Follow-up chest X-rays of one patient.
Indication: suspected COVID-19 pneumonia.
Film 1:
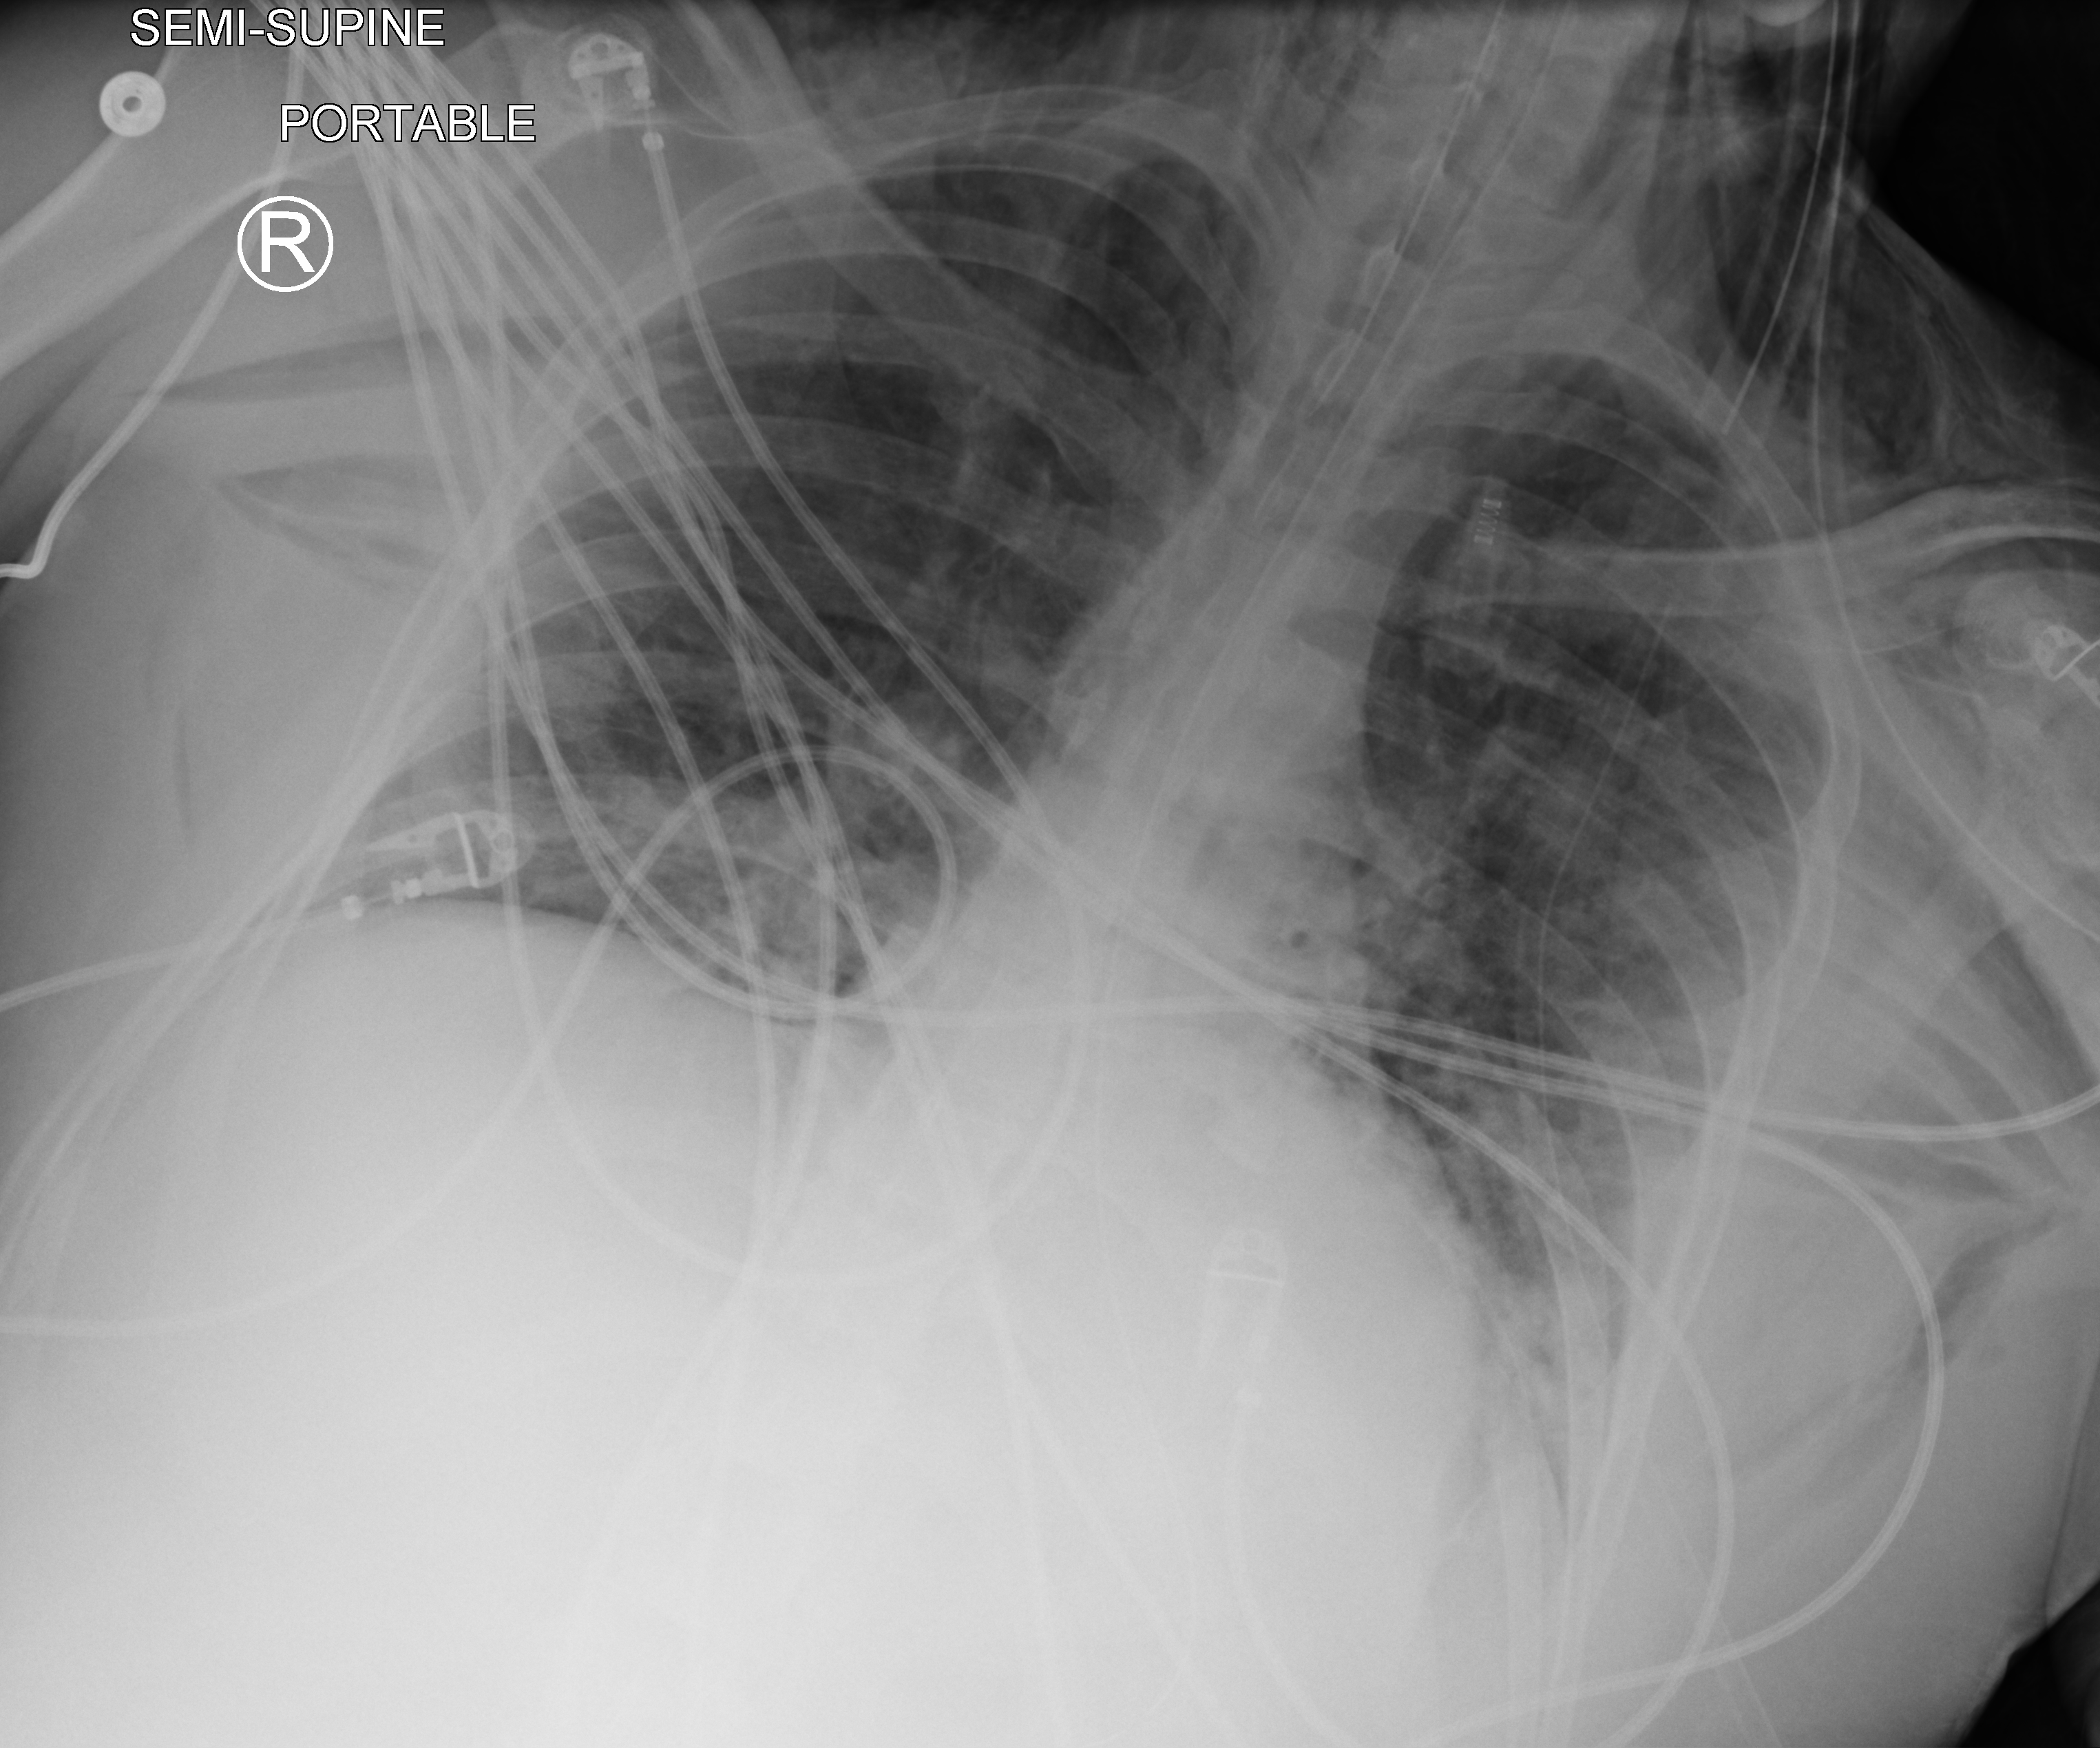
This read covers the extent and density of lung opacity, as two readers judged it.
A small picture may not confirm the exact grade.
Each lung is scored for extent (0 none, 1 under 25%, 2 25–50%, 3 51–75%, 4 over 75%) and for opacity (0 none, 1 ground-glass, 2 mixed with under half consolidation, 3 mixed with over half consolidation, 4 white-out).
Reader 1: extent right 2, left 2 (total 4); opacity right 2, left 2 (total 4).
Reader 2: extent right 1, left 1 (total 2); opacity right 1, left 2 (total 3).
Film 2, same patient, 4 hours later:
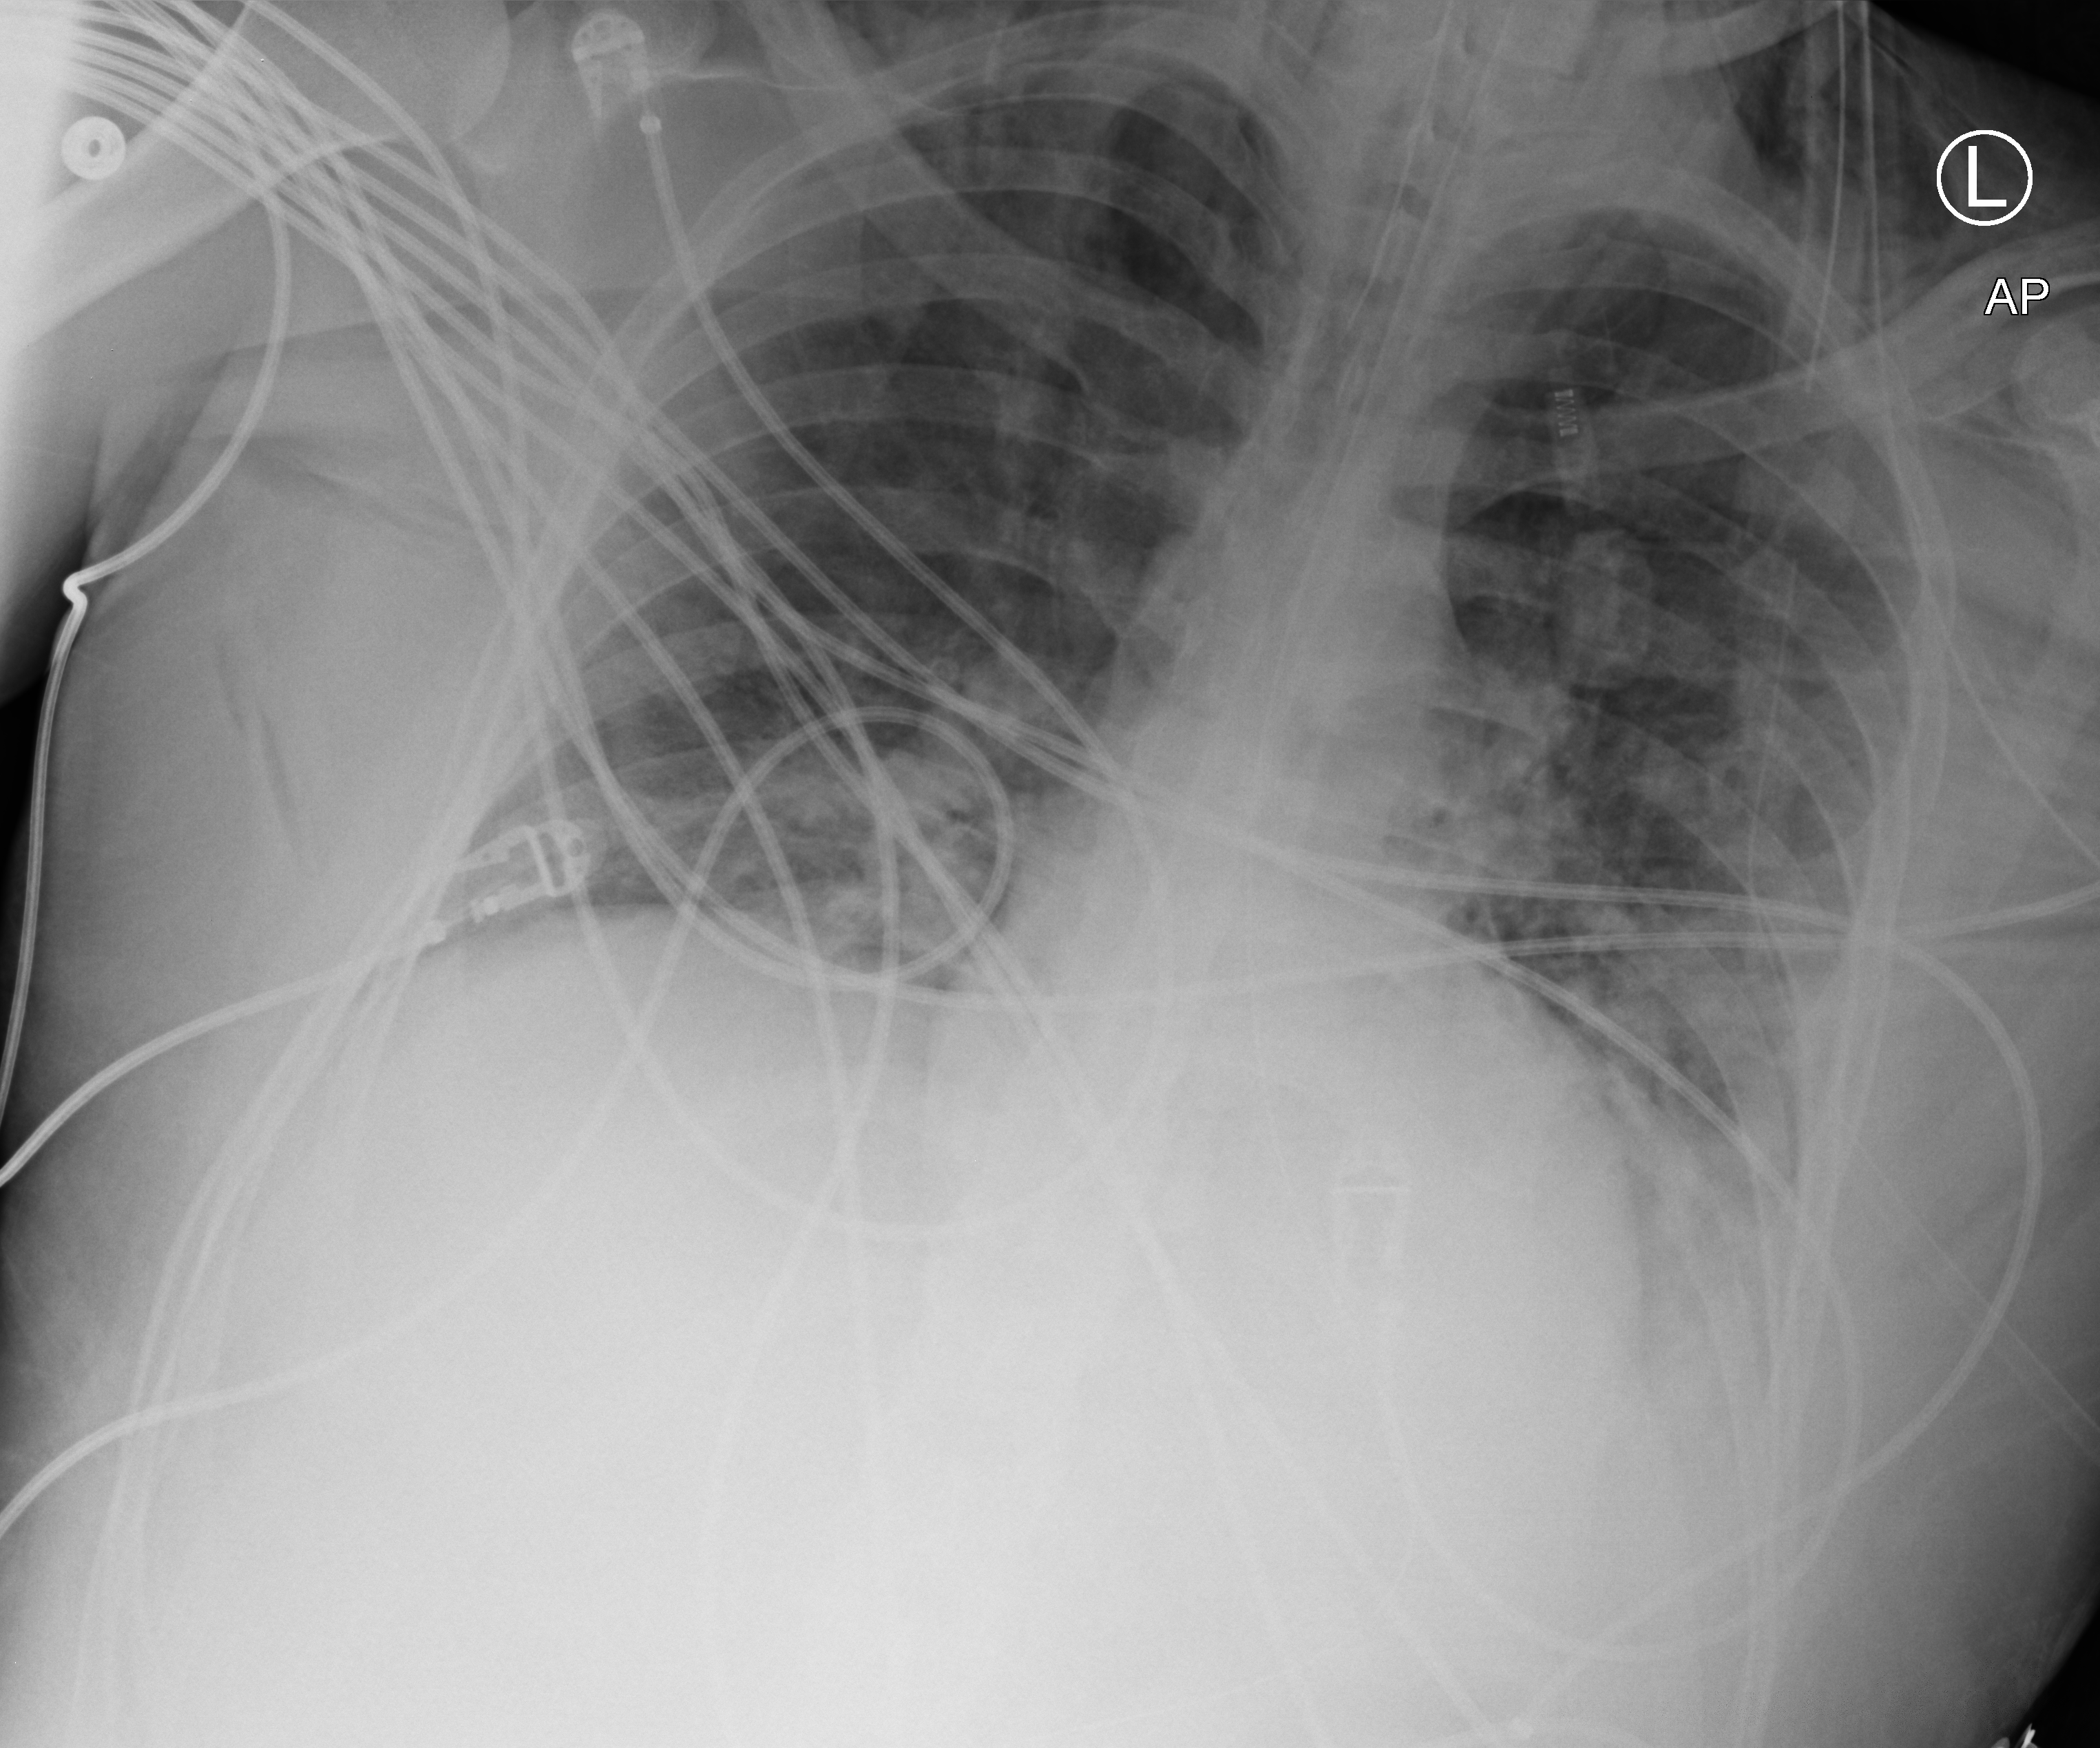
Reader 1: extent right 1, left 2 (total 3); opacity right 1, left 2 (total 3).
Reader 2: extent right 1, left 2 (total 3); opacity right 1, left 2 (total 3).
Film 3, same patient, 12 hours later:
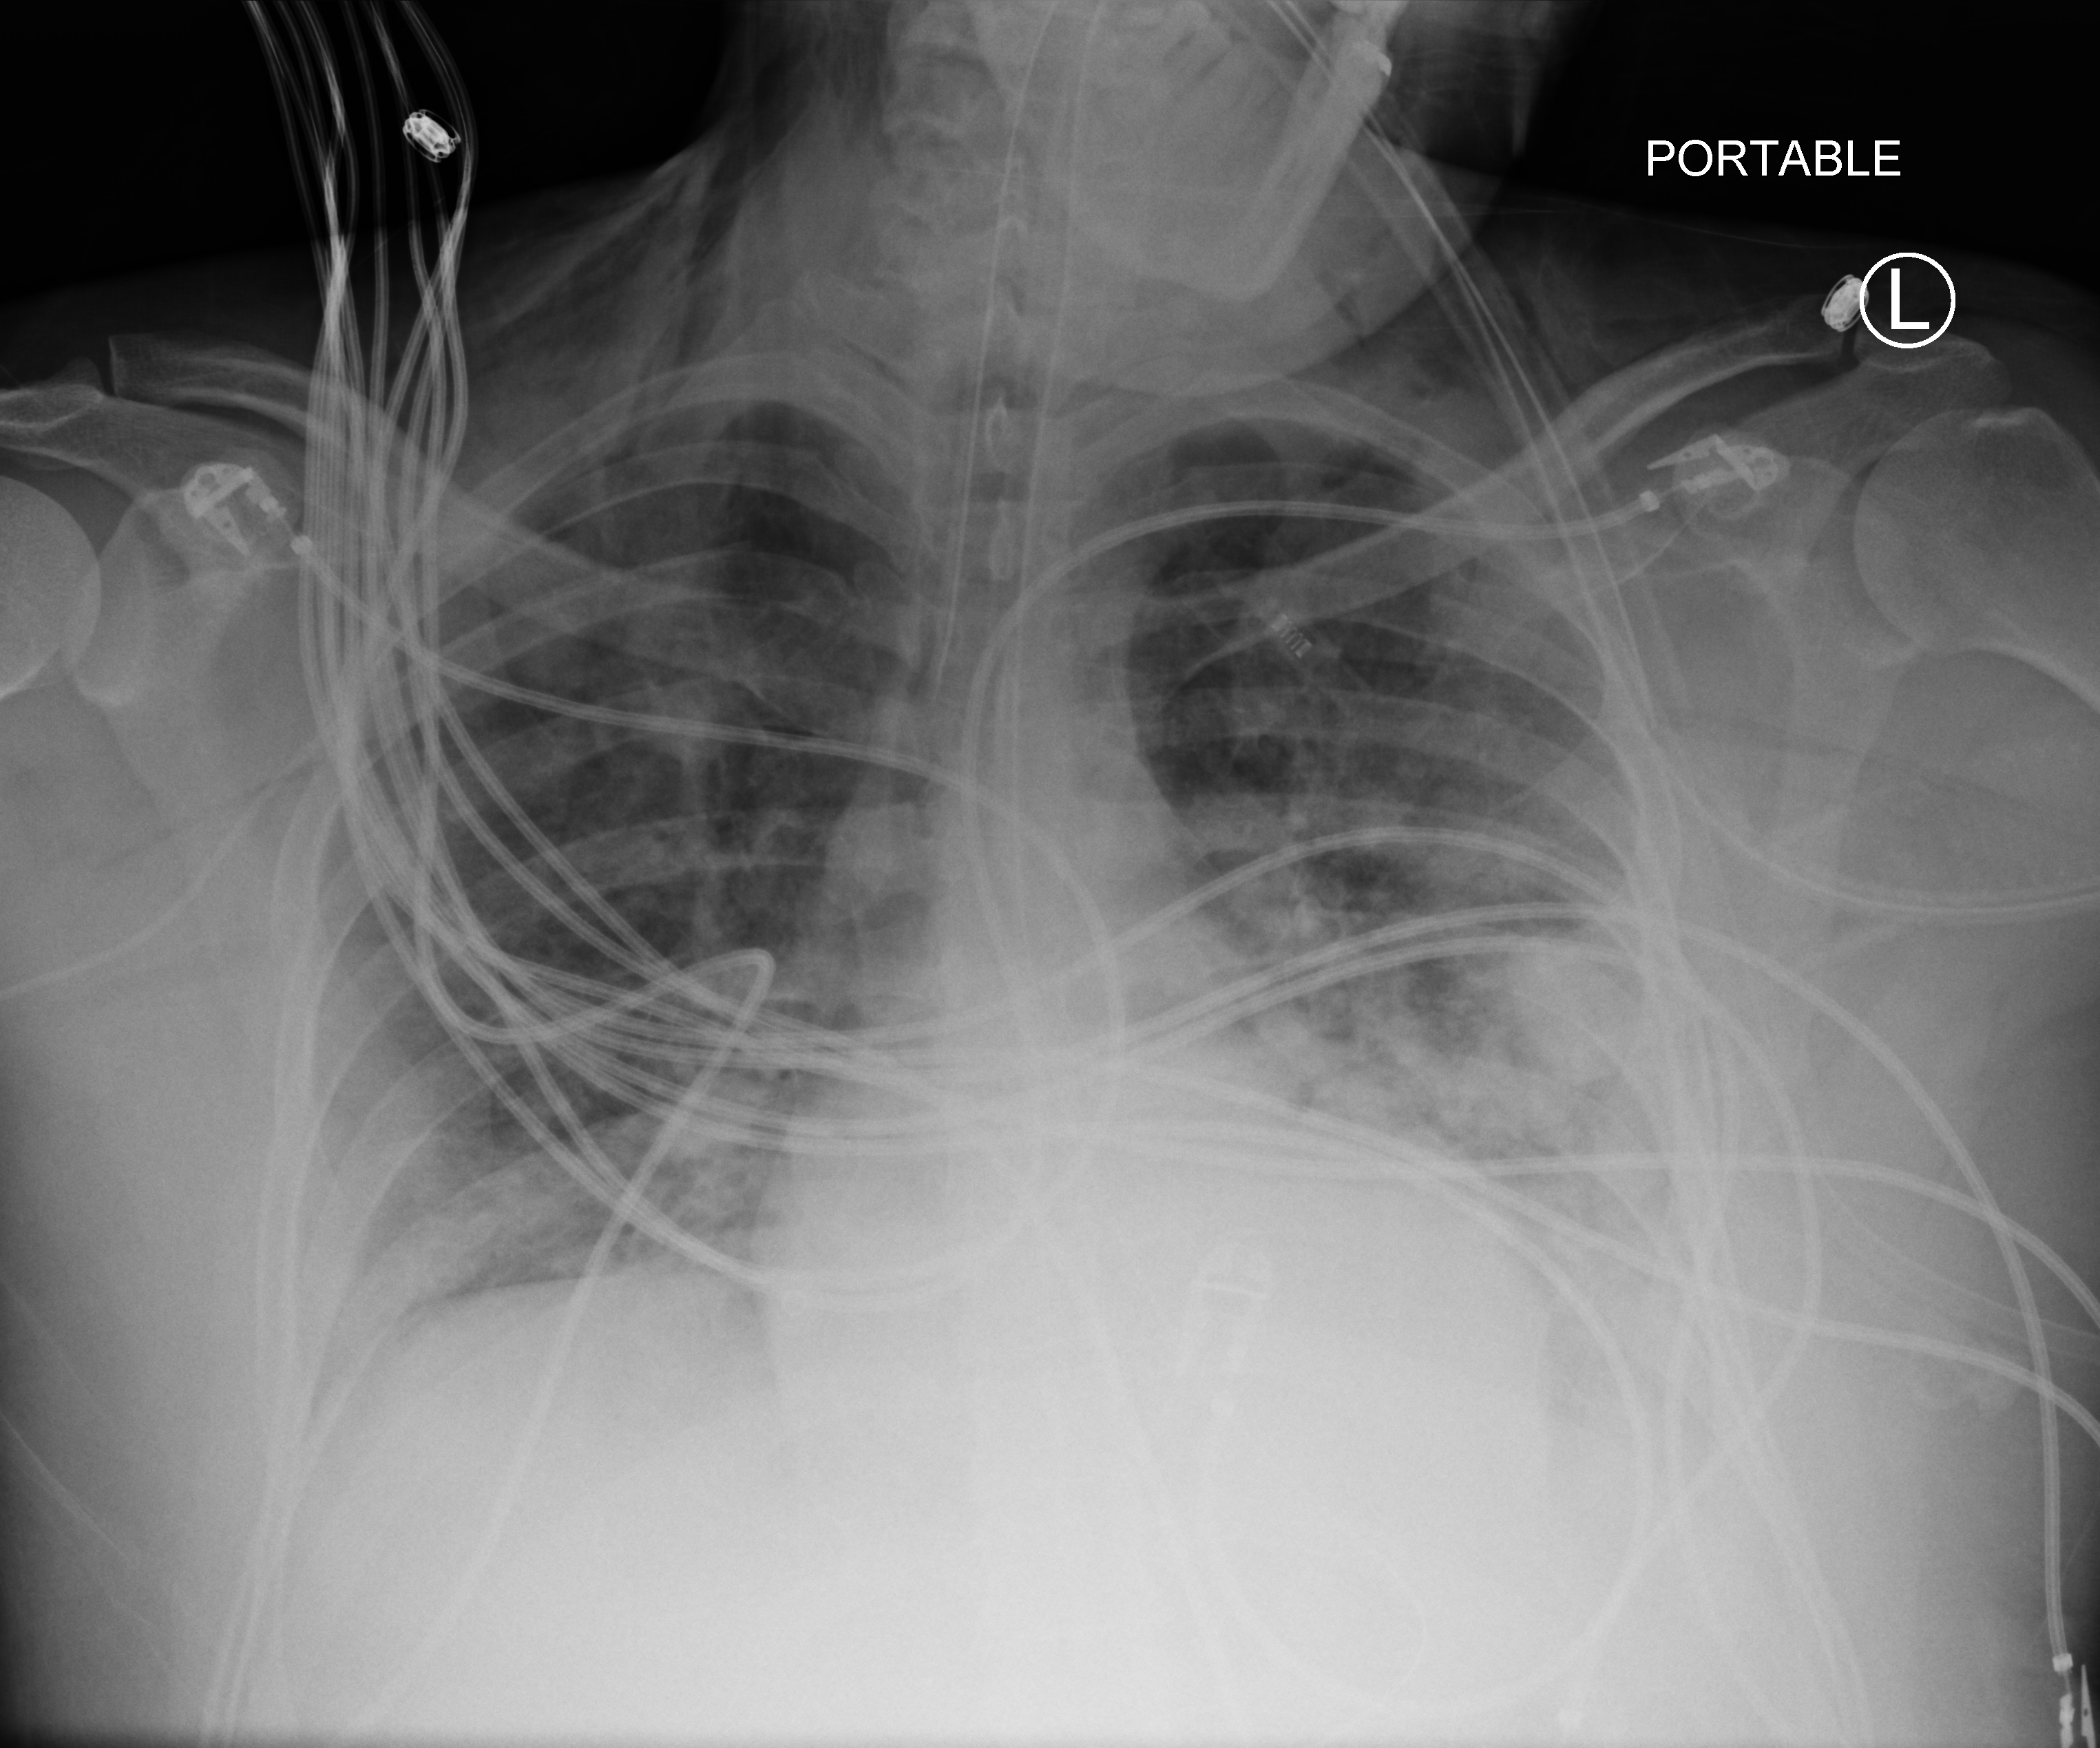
Reader 1: extent right 2, left 2 (total 4); opacity right 2, left 3 (total 5).
Reader 2: extent right 1, left 3 (total 4); opacity right 1, left 3 (total 4).
Mean total extent rose from 3 of 8 on the first film to 4 on the last.